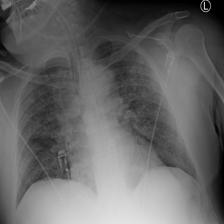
Frontal chest radiograph.
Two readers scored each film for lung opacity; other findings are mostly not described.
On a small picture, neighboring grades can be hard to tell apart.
Right lung: mixed opacity, mostly ground-glass, involving 51–100% (readers differ). Left lung: mixed opacity, mostly ground-glass, involving 51–100% (readers differ).